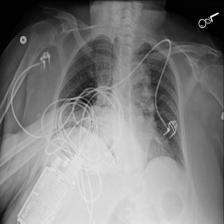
Frontal chest radiograph.
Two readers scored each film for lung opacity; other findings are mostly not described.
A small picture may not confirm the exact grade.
Right lung: mixed opacity, mostly ground-glass, involving under 25%. Left lung: clear to one reader; mixed opacity, mostly ground-glass involving under 25% to the other.
Note: hands obscure the right lung.